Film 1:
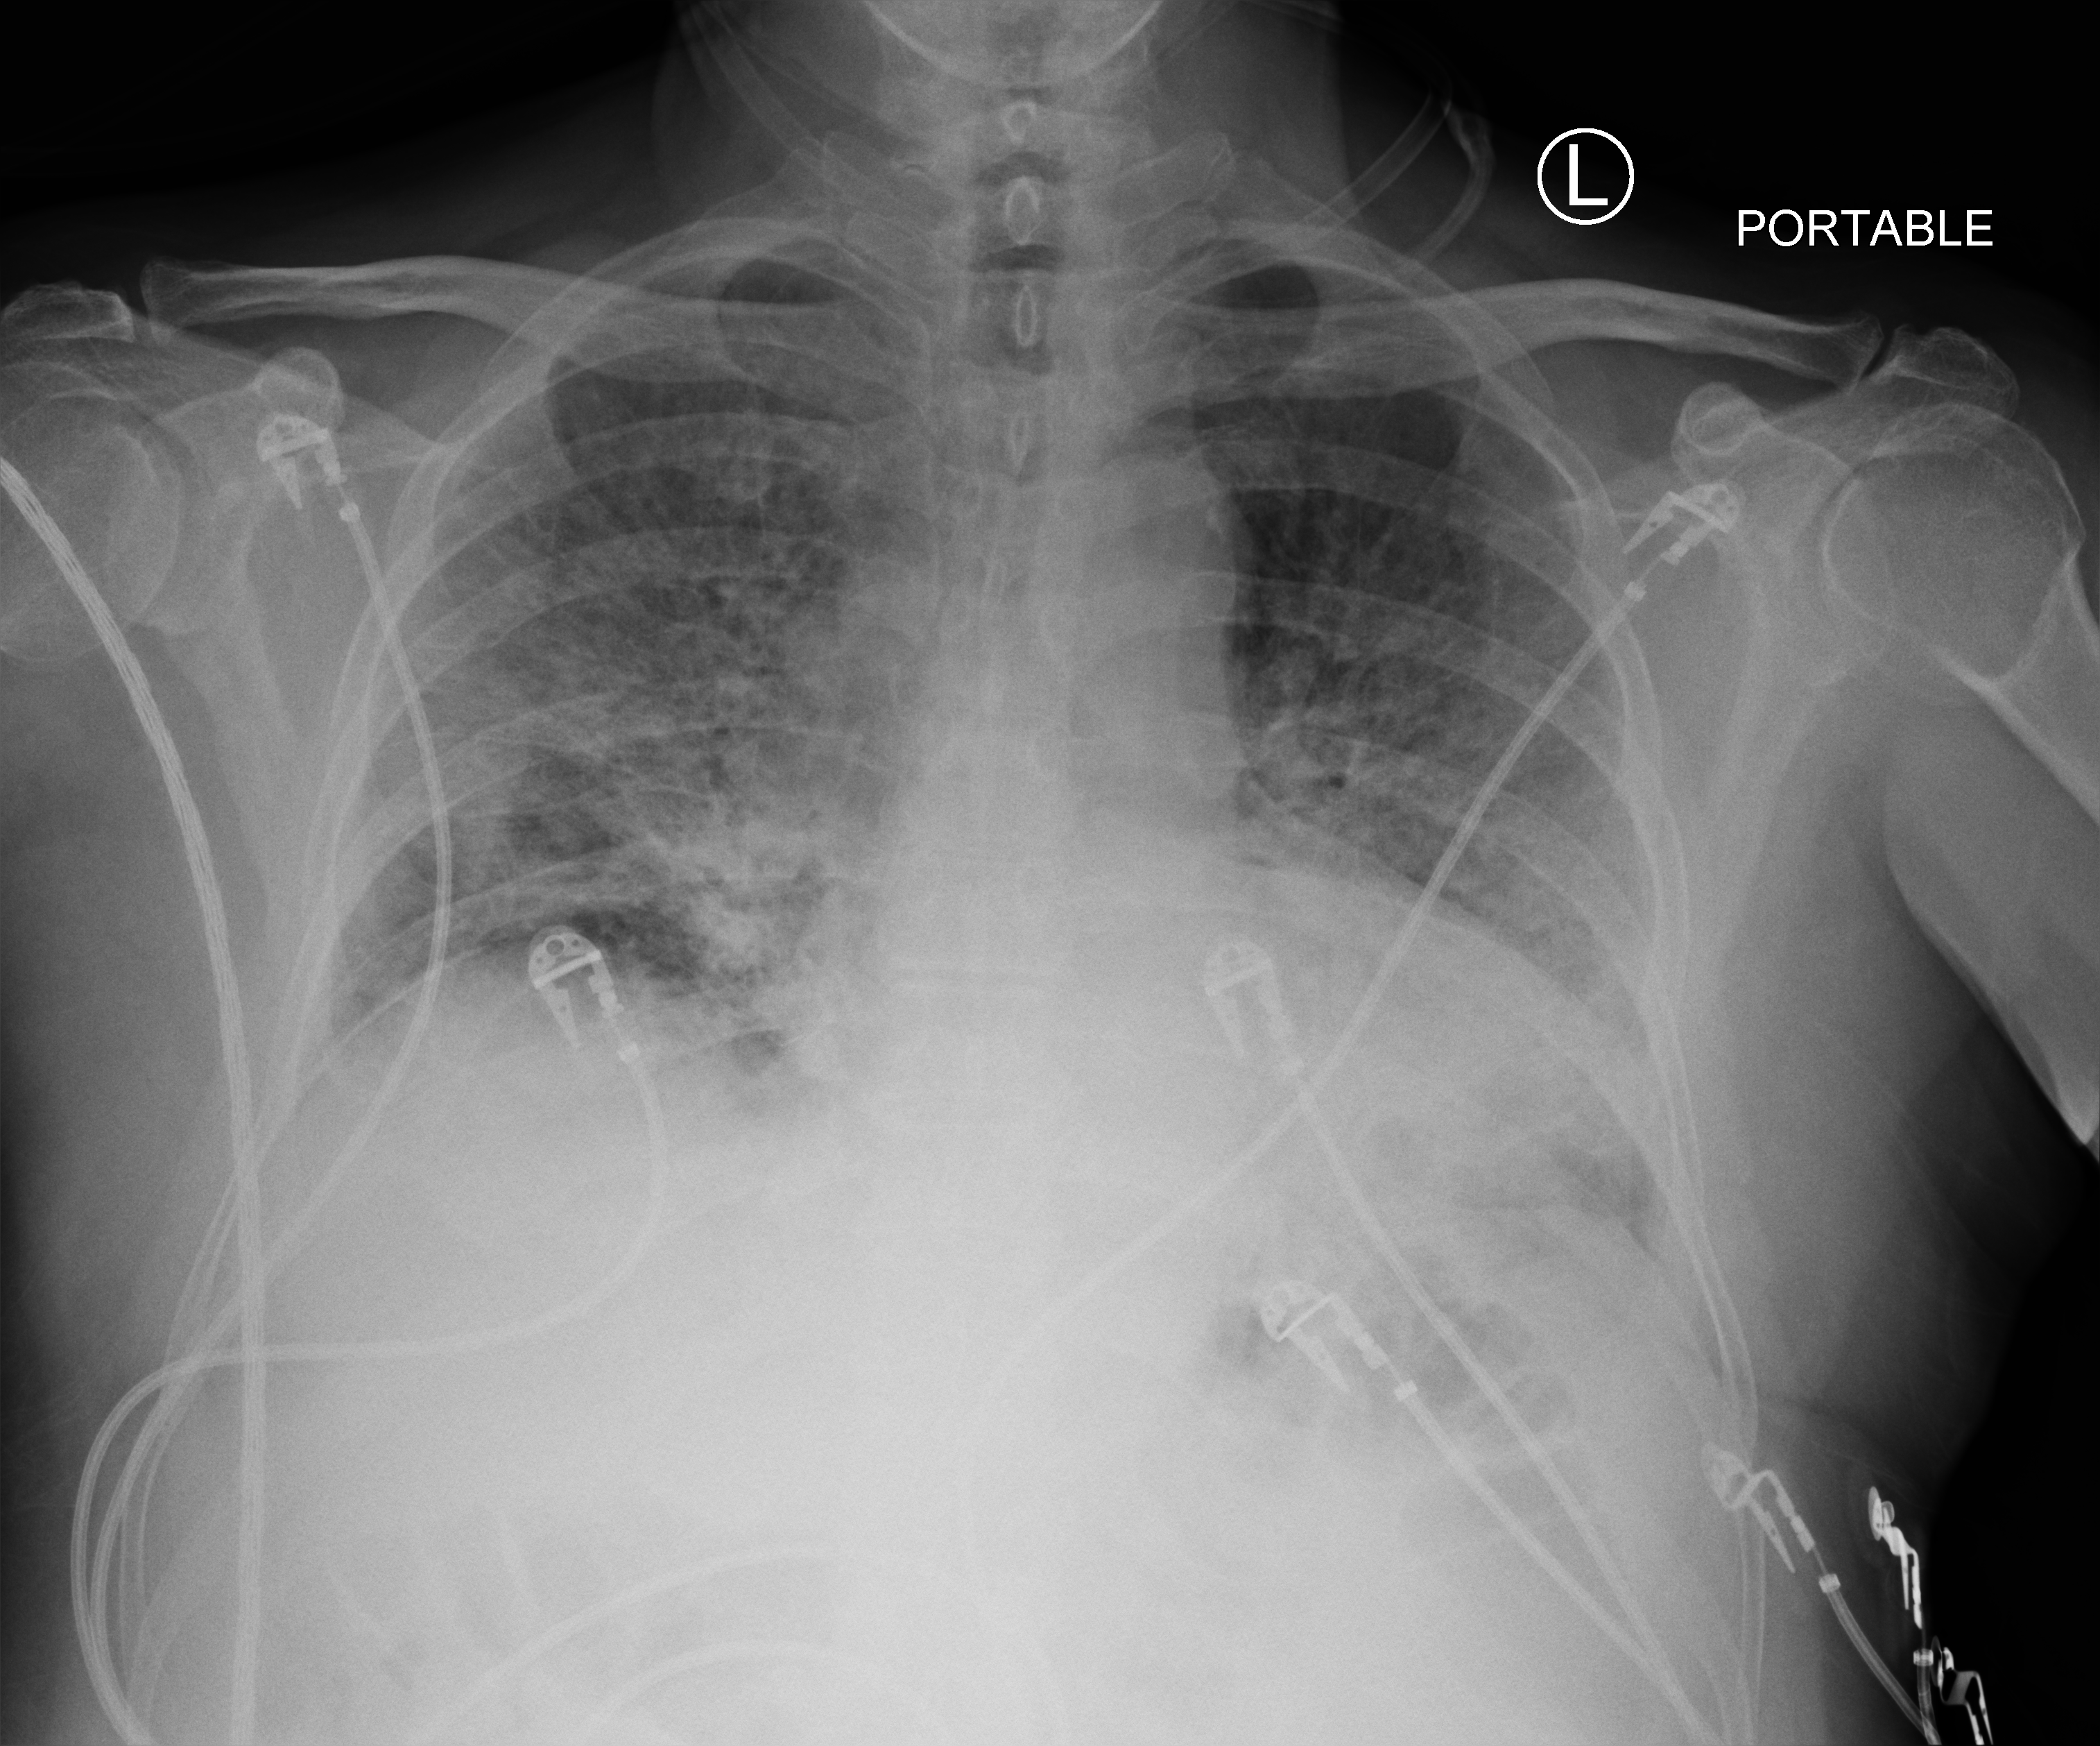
Chest X-ray, frontal view.
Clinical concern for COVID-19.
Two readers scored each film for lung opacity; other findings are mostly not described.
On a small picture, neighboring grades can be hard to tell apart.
Right lung: one reader saw mixed opacity, mostly consolidation, involving over 75%; the other saw mixed opacity, mostly ground-glass, involving over 75%. Left lung: one reader saw mixed opacity, mostly consolidation, involving 51–75%; the other saw mixed opacity, mostly ground-glass, involving 51–75%.
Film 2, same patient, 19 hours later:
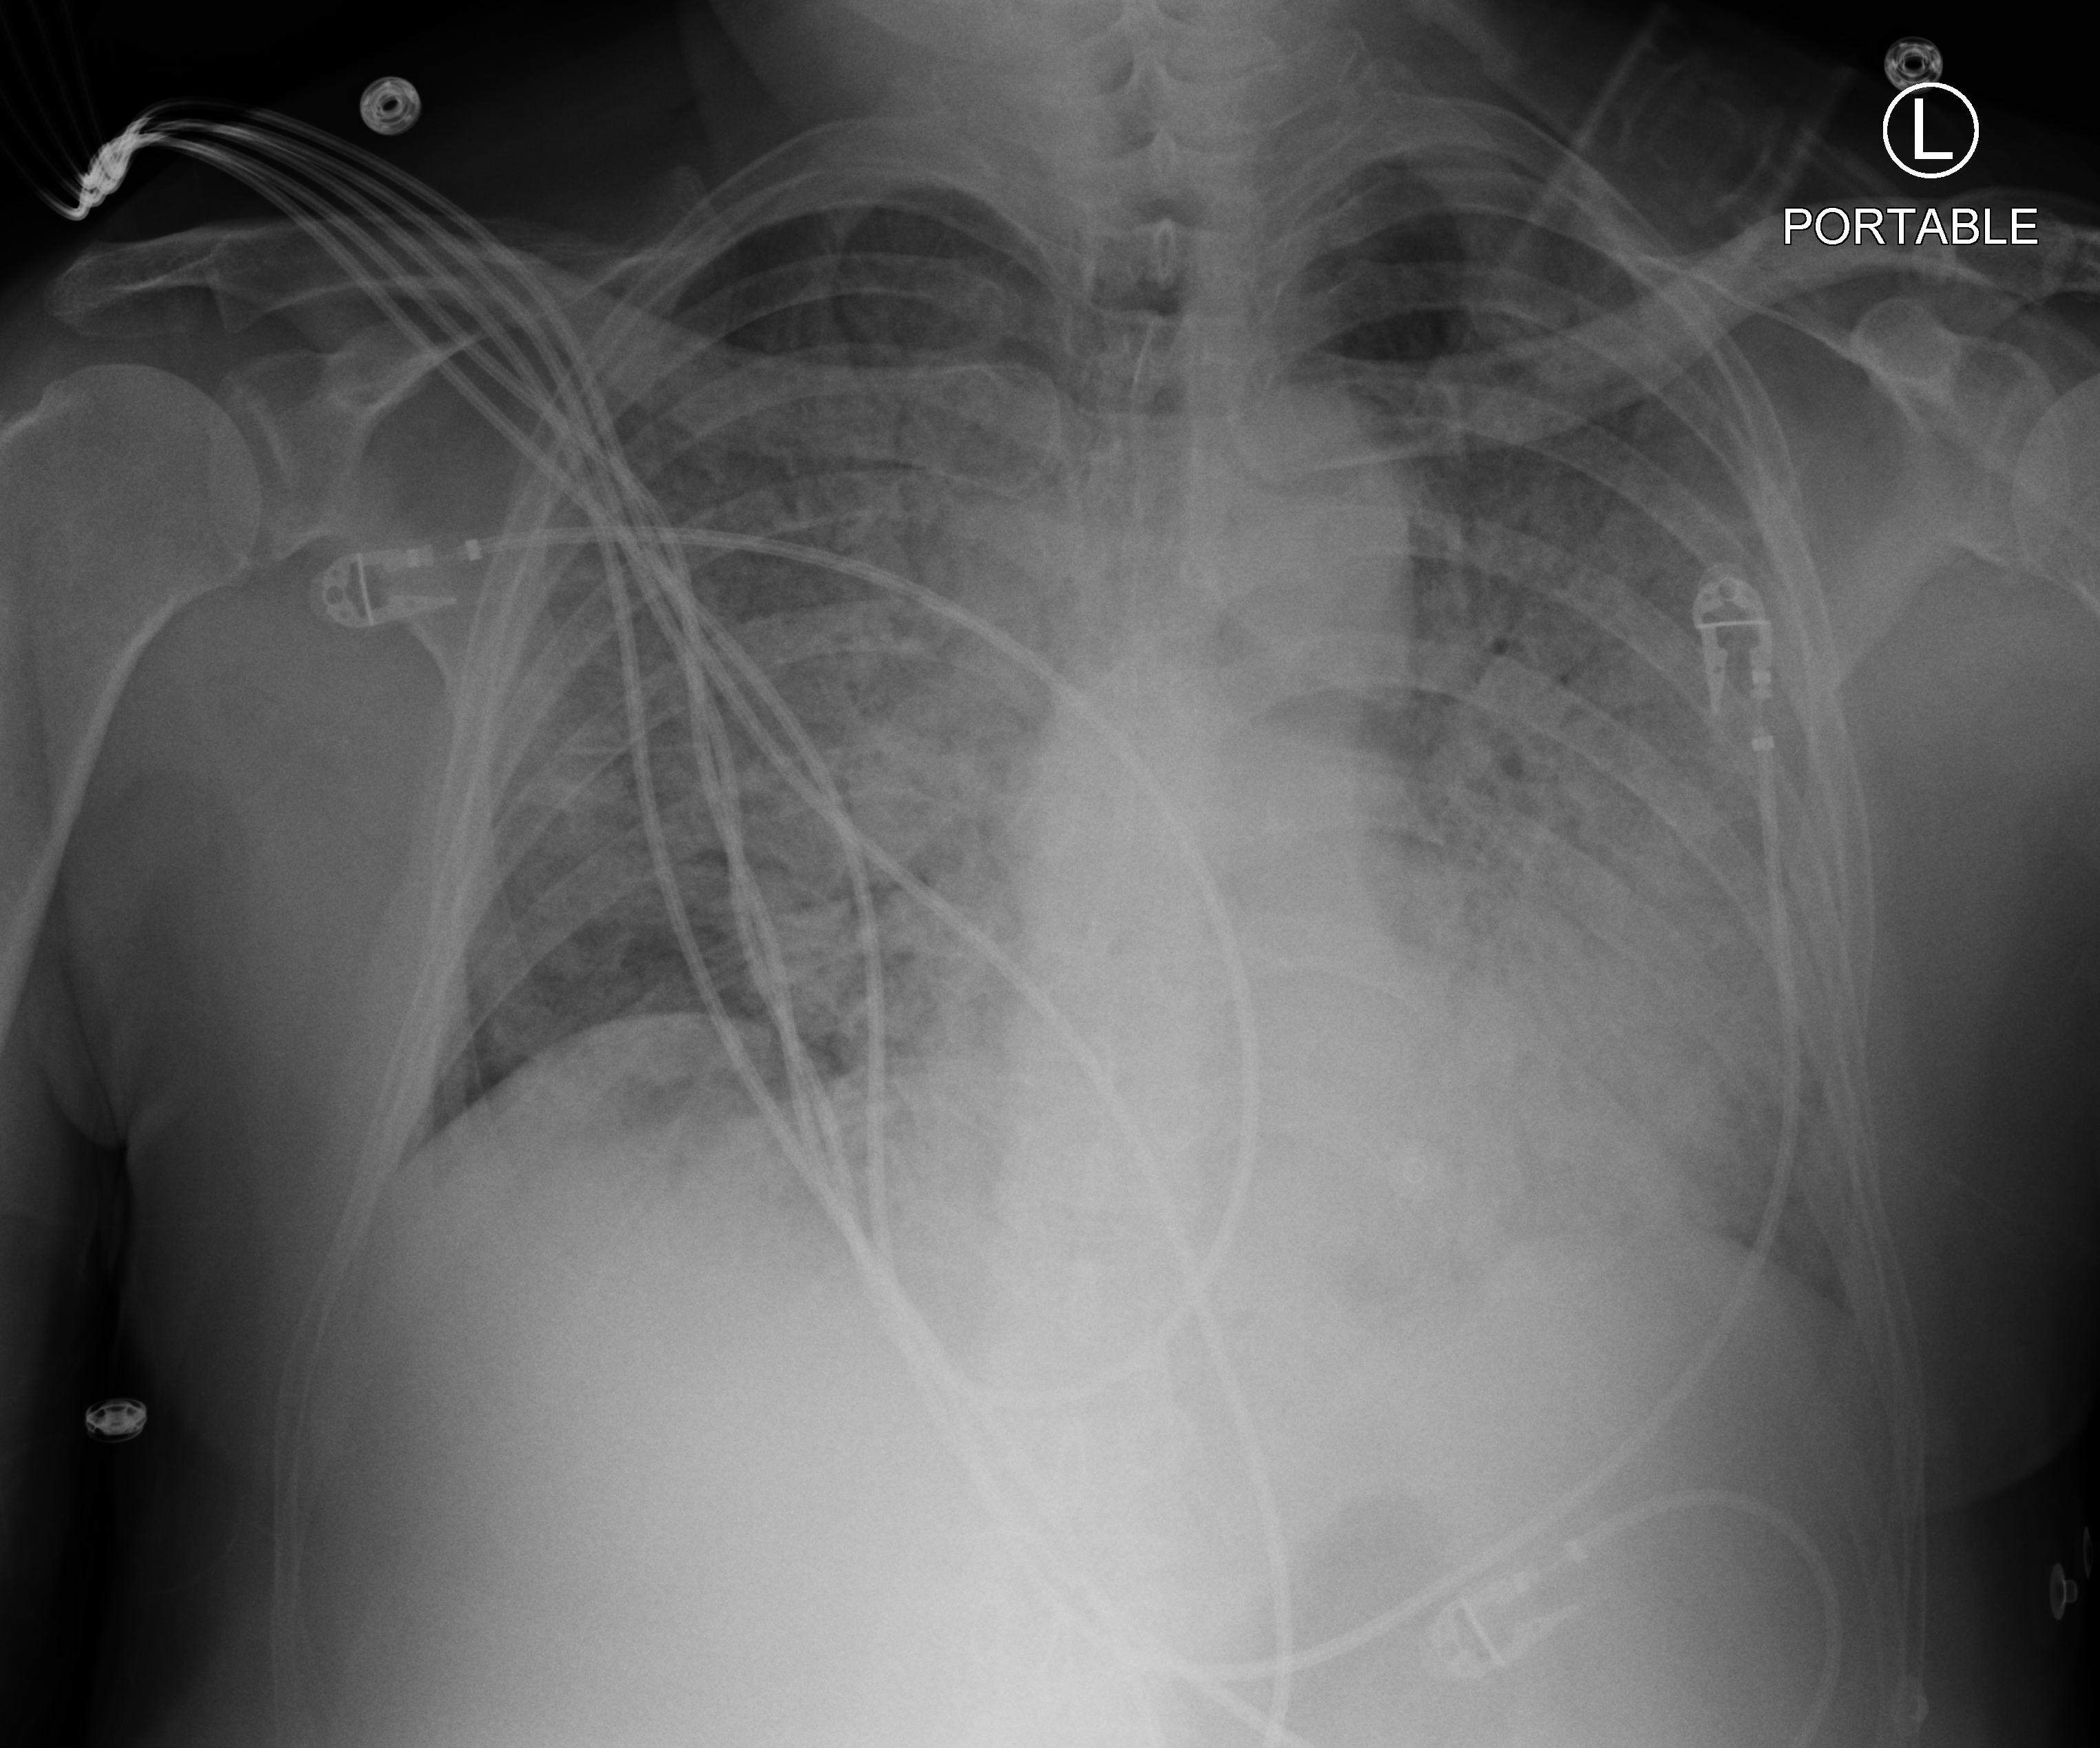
Right lung: mixed opacity, mostly consolidation, involving over 75%. Left lung: mixed opacity, mostly consolidation, involving over 75%.
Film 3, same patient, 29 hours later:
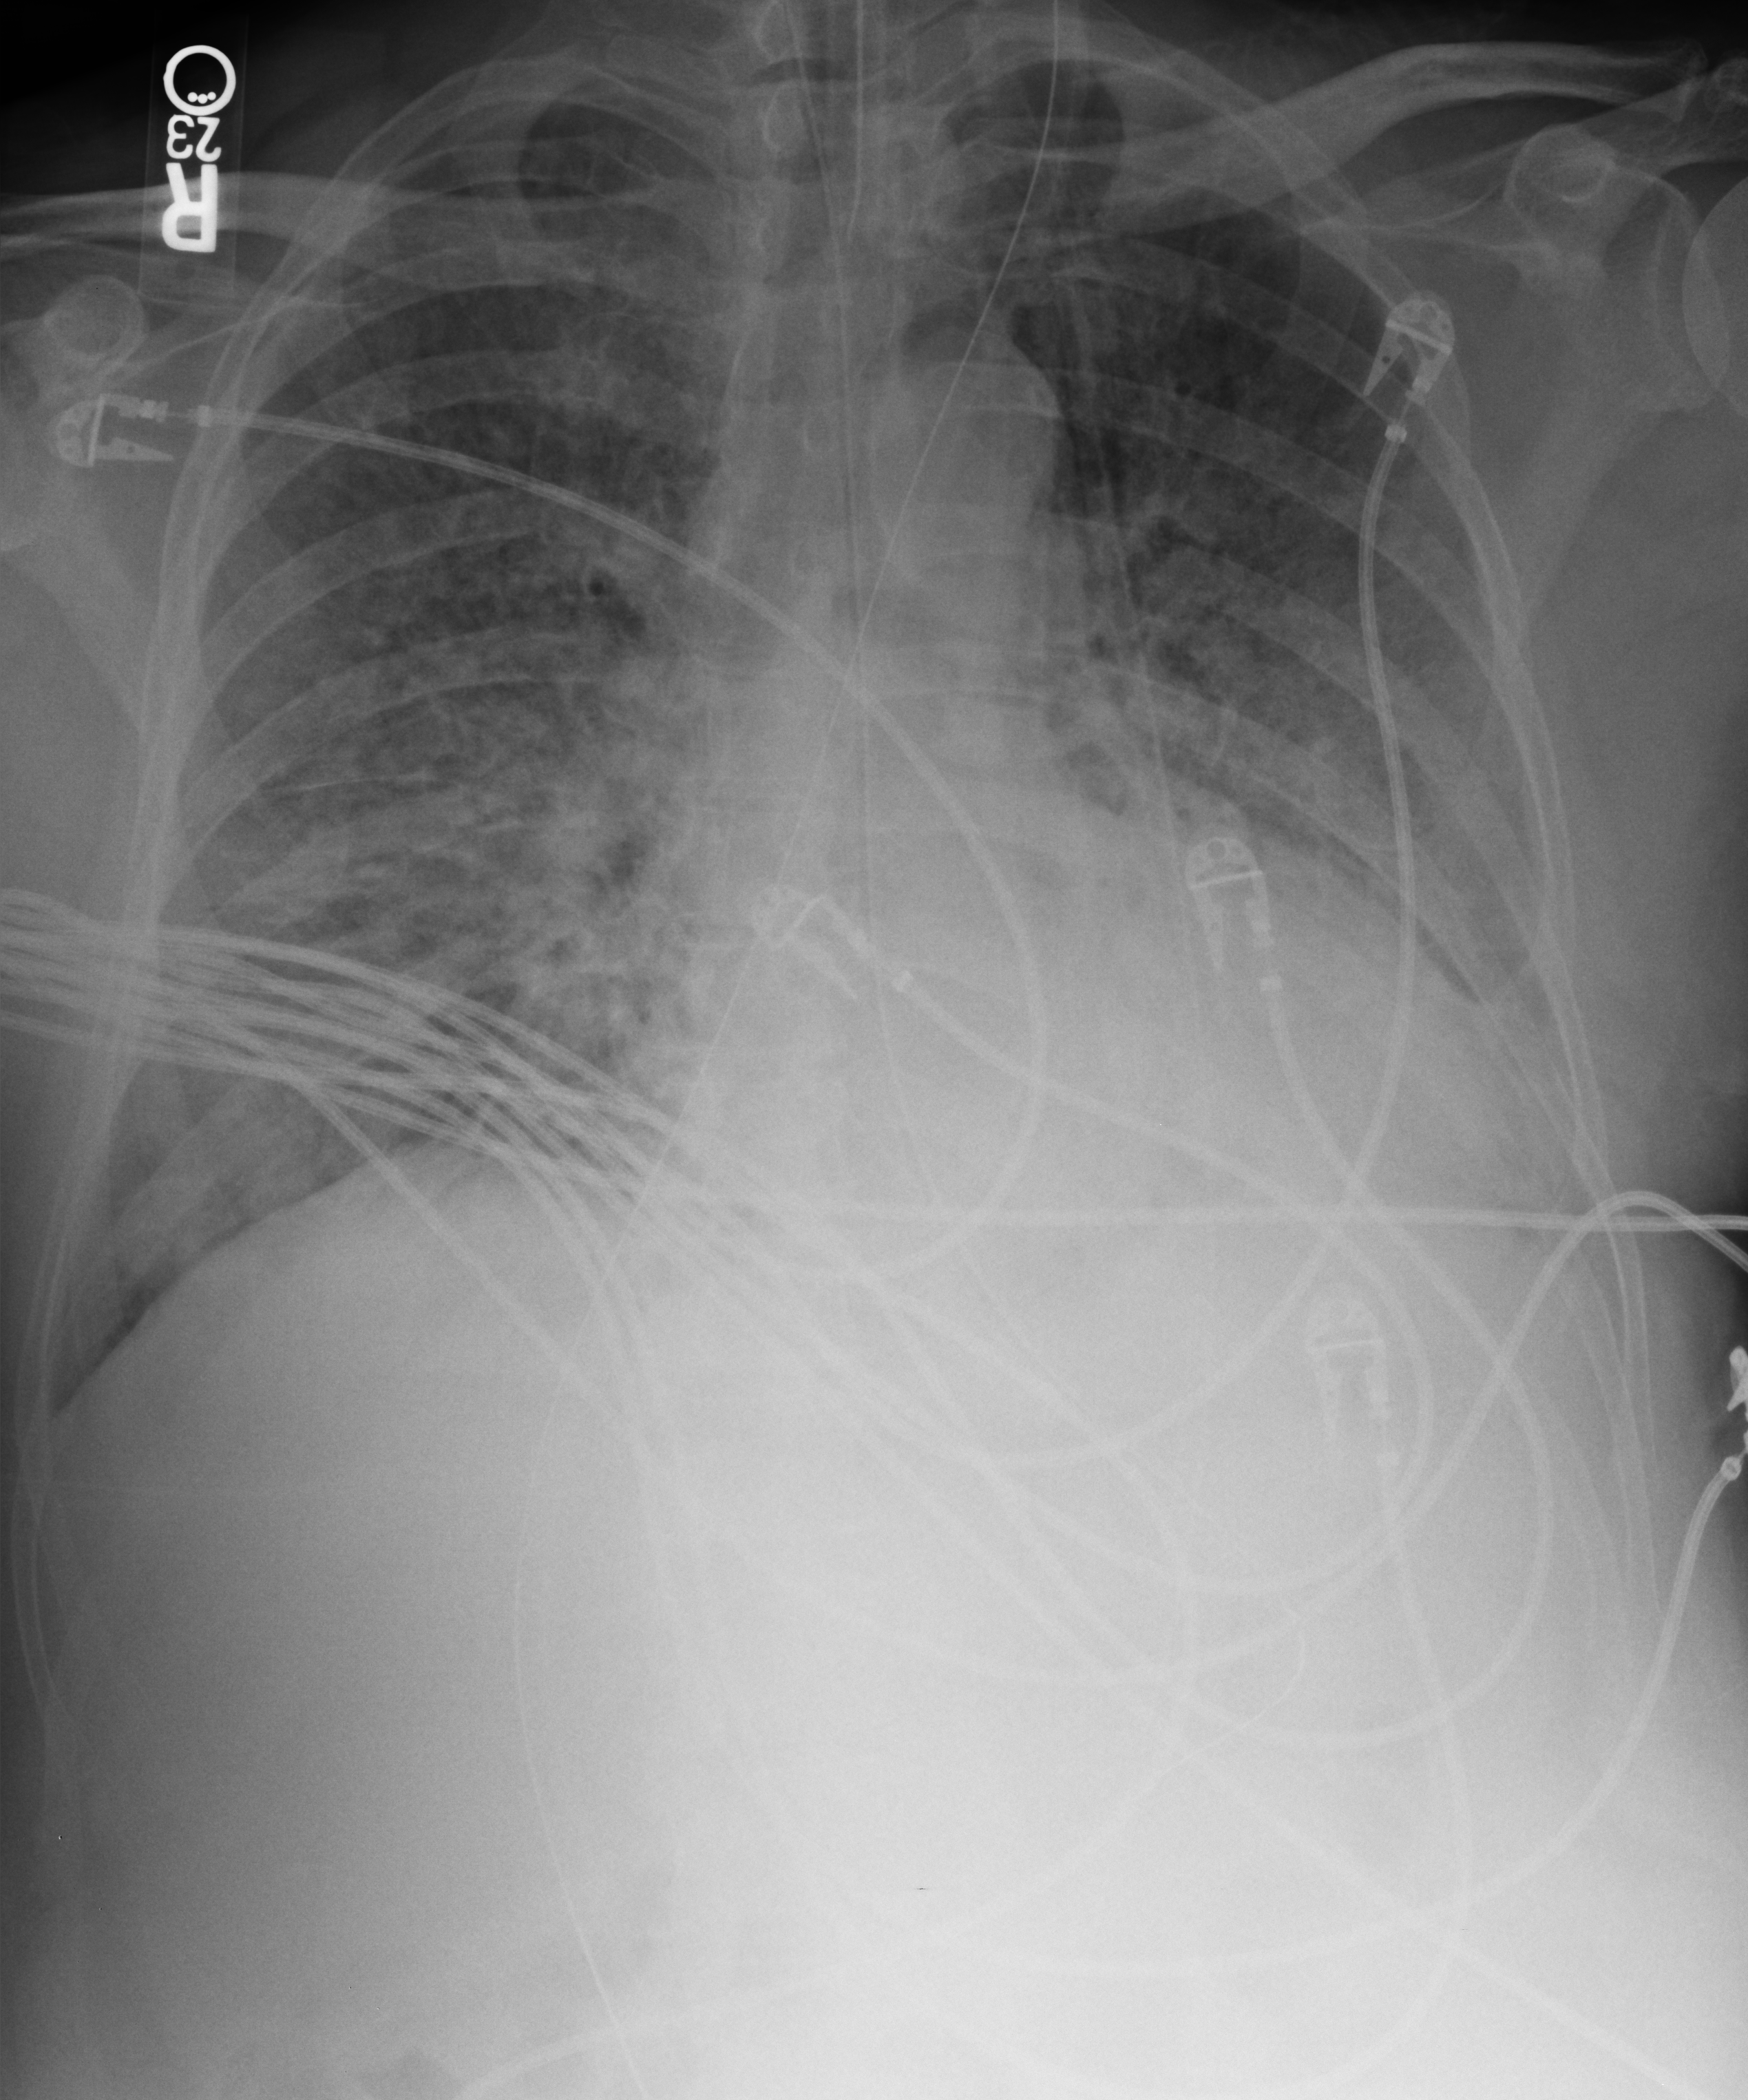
Right lung: mixed opacity, mostly ground-glass, involving over 75%. Left lung: mixed opacity, mostly ground-glass, involving over 75%.
From the first film to the last, mean total extent rose from 7 to 8 of 8.